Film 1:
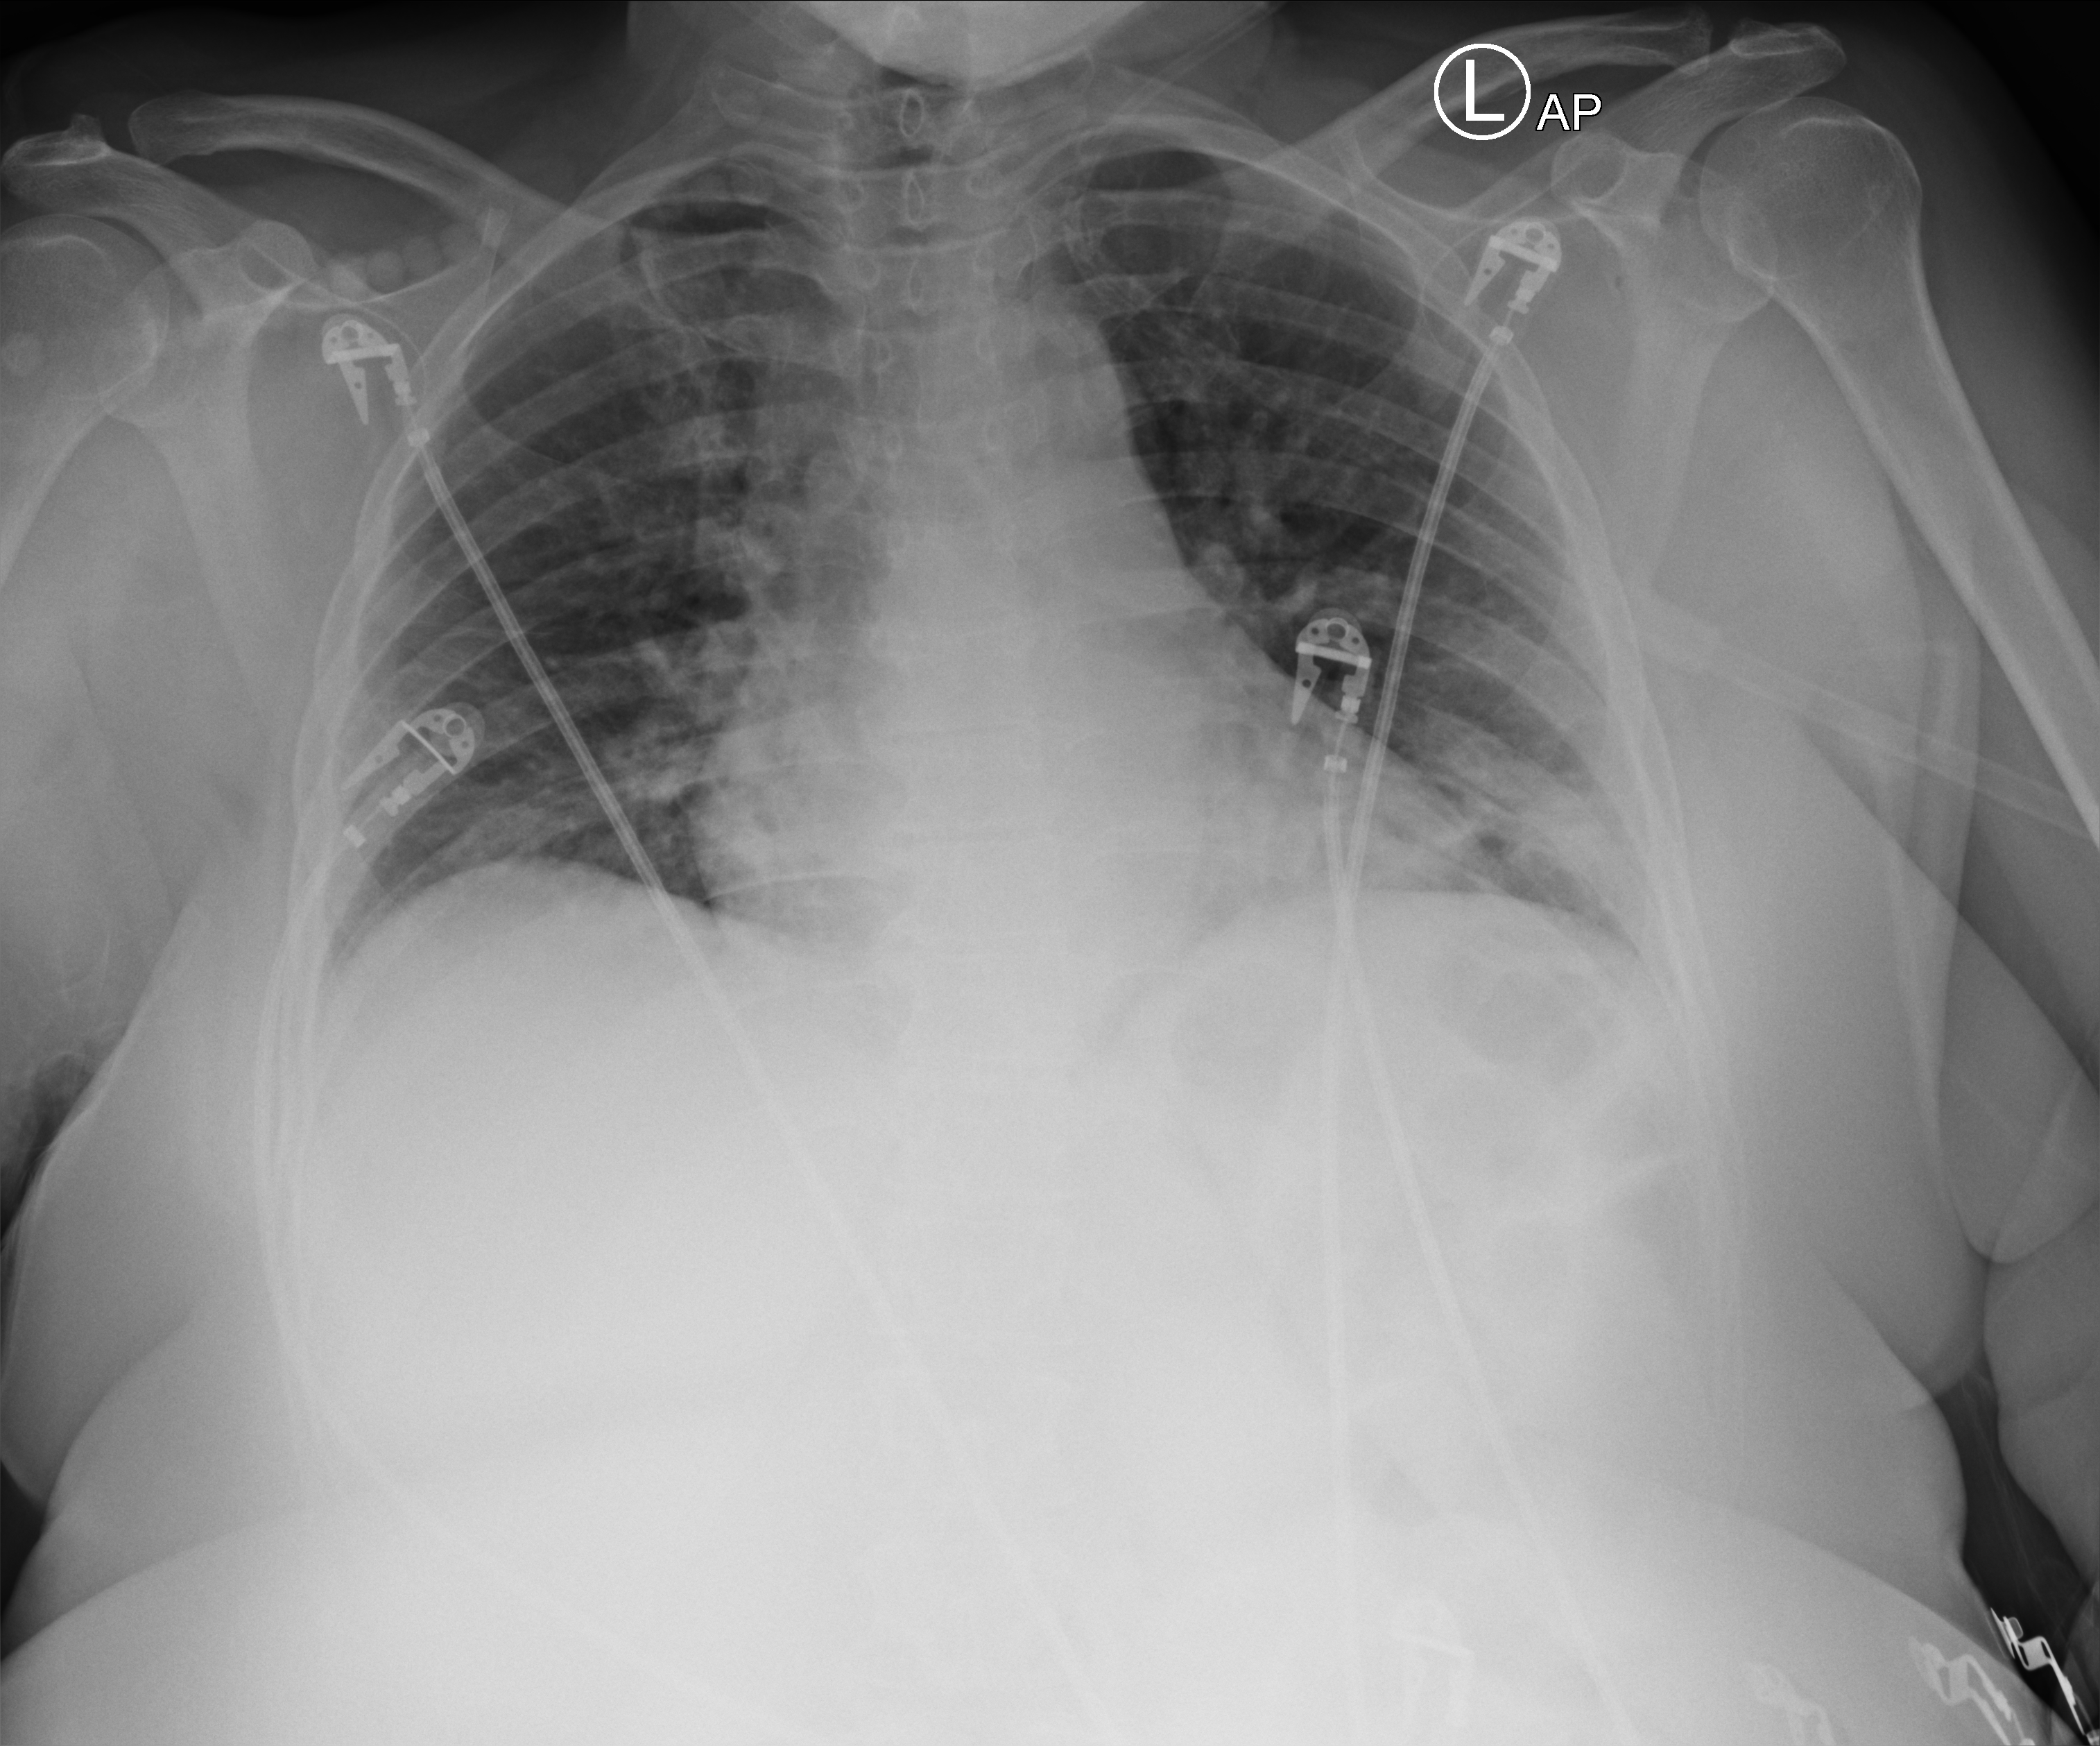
Frontal chest radiograph.
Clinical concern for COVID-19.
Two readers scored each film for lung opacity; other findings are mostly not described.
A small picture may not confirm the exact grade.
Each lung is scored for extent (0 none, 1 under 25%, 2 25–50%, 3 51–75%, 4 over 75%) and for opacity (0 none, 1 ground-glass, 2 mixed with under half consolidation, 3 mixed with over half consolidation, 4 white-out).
Reader 1: extent right 2, left 2 (total 4); opacity right 1, left 3 (total 4).
Reader 2: extent right 2, left 2 (total 4); opacity right 1, left 2 (total 3).
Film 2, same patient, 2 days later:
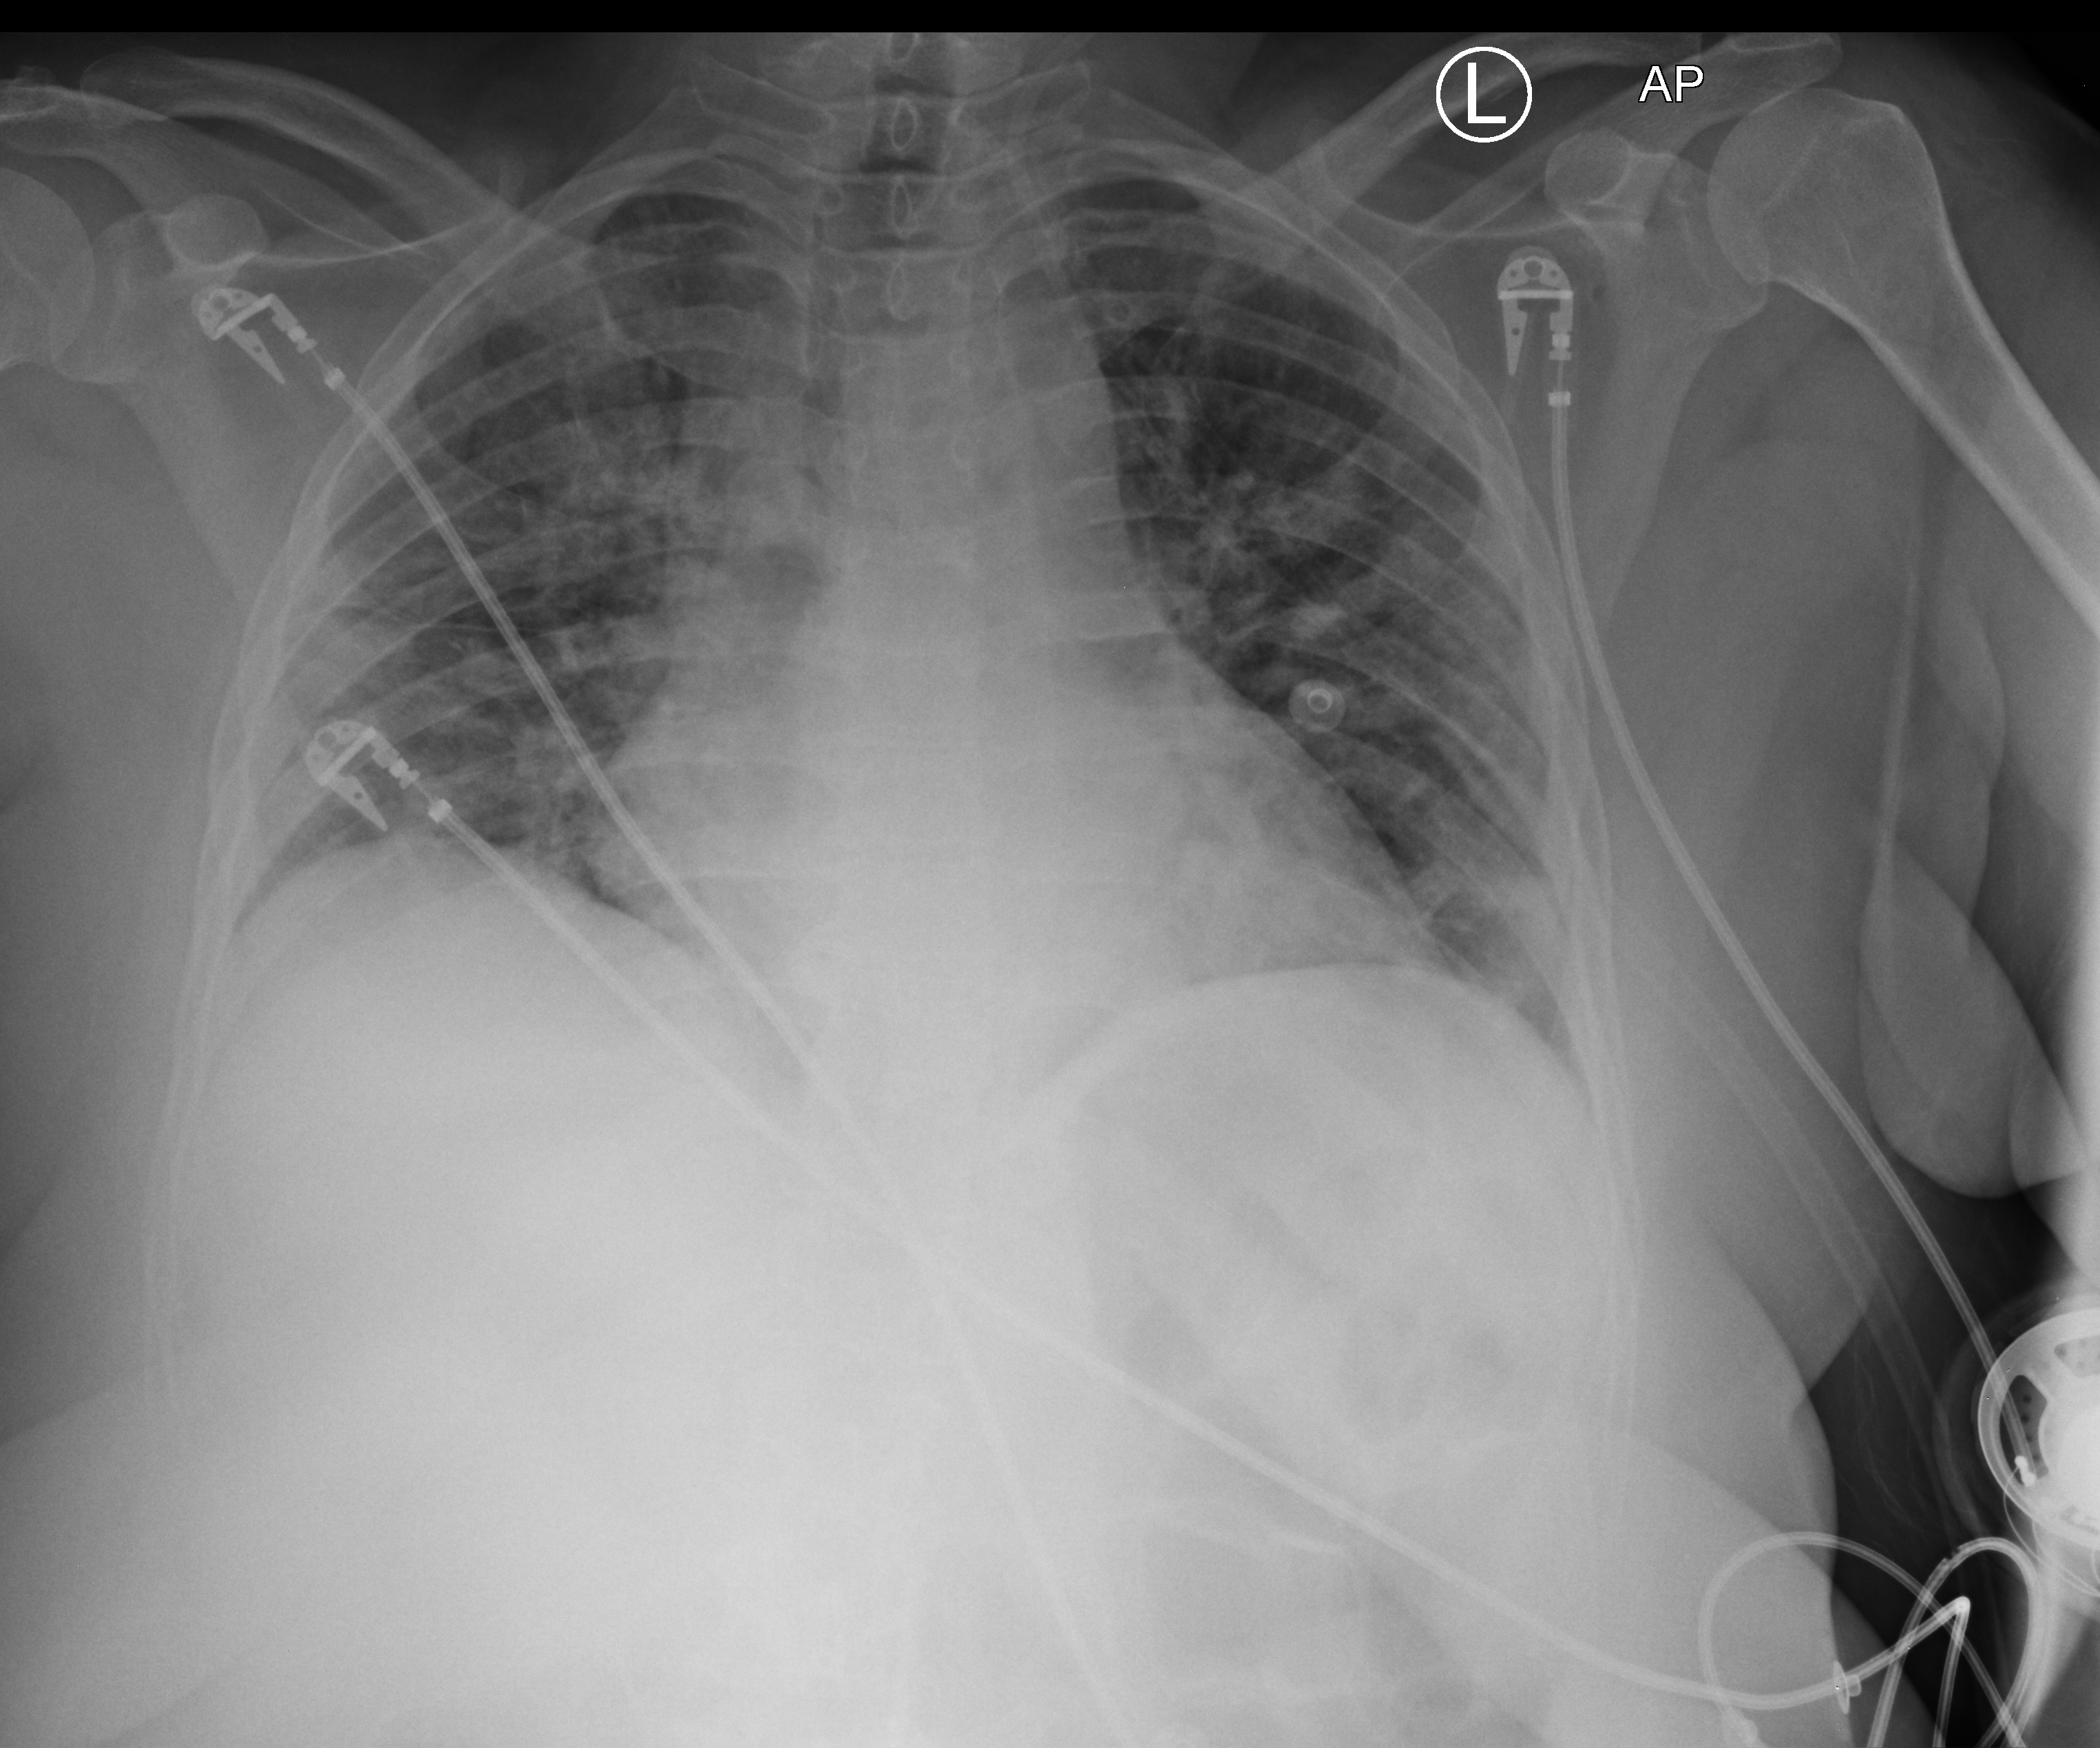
Reader 1: extent right 3, left 3 (total 6); opacity right 2, left 2 (total 4).
Reader 2: extent right 4, left 4 (total 8); opacity right 2, left 2 (total 4).
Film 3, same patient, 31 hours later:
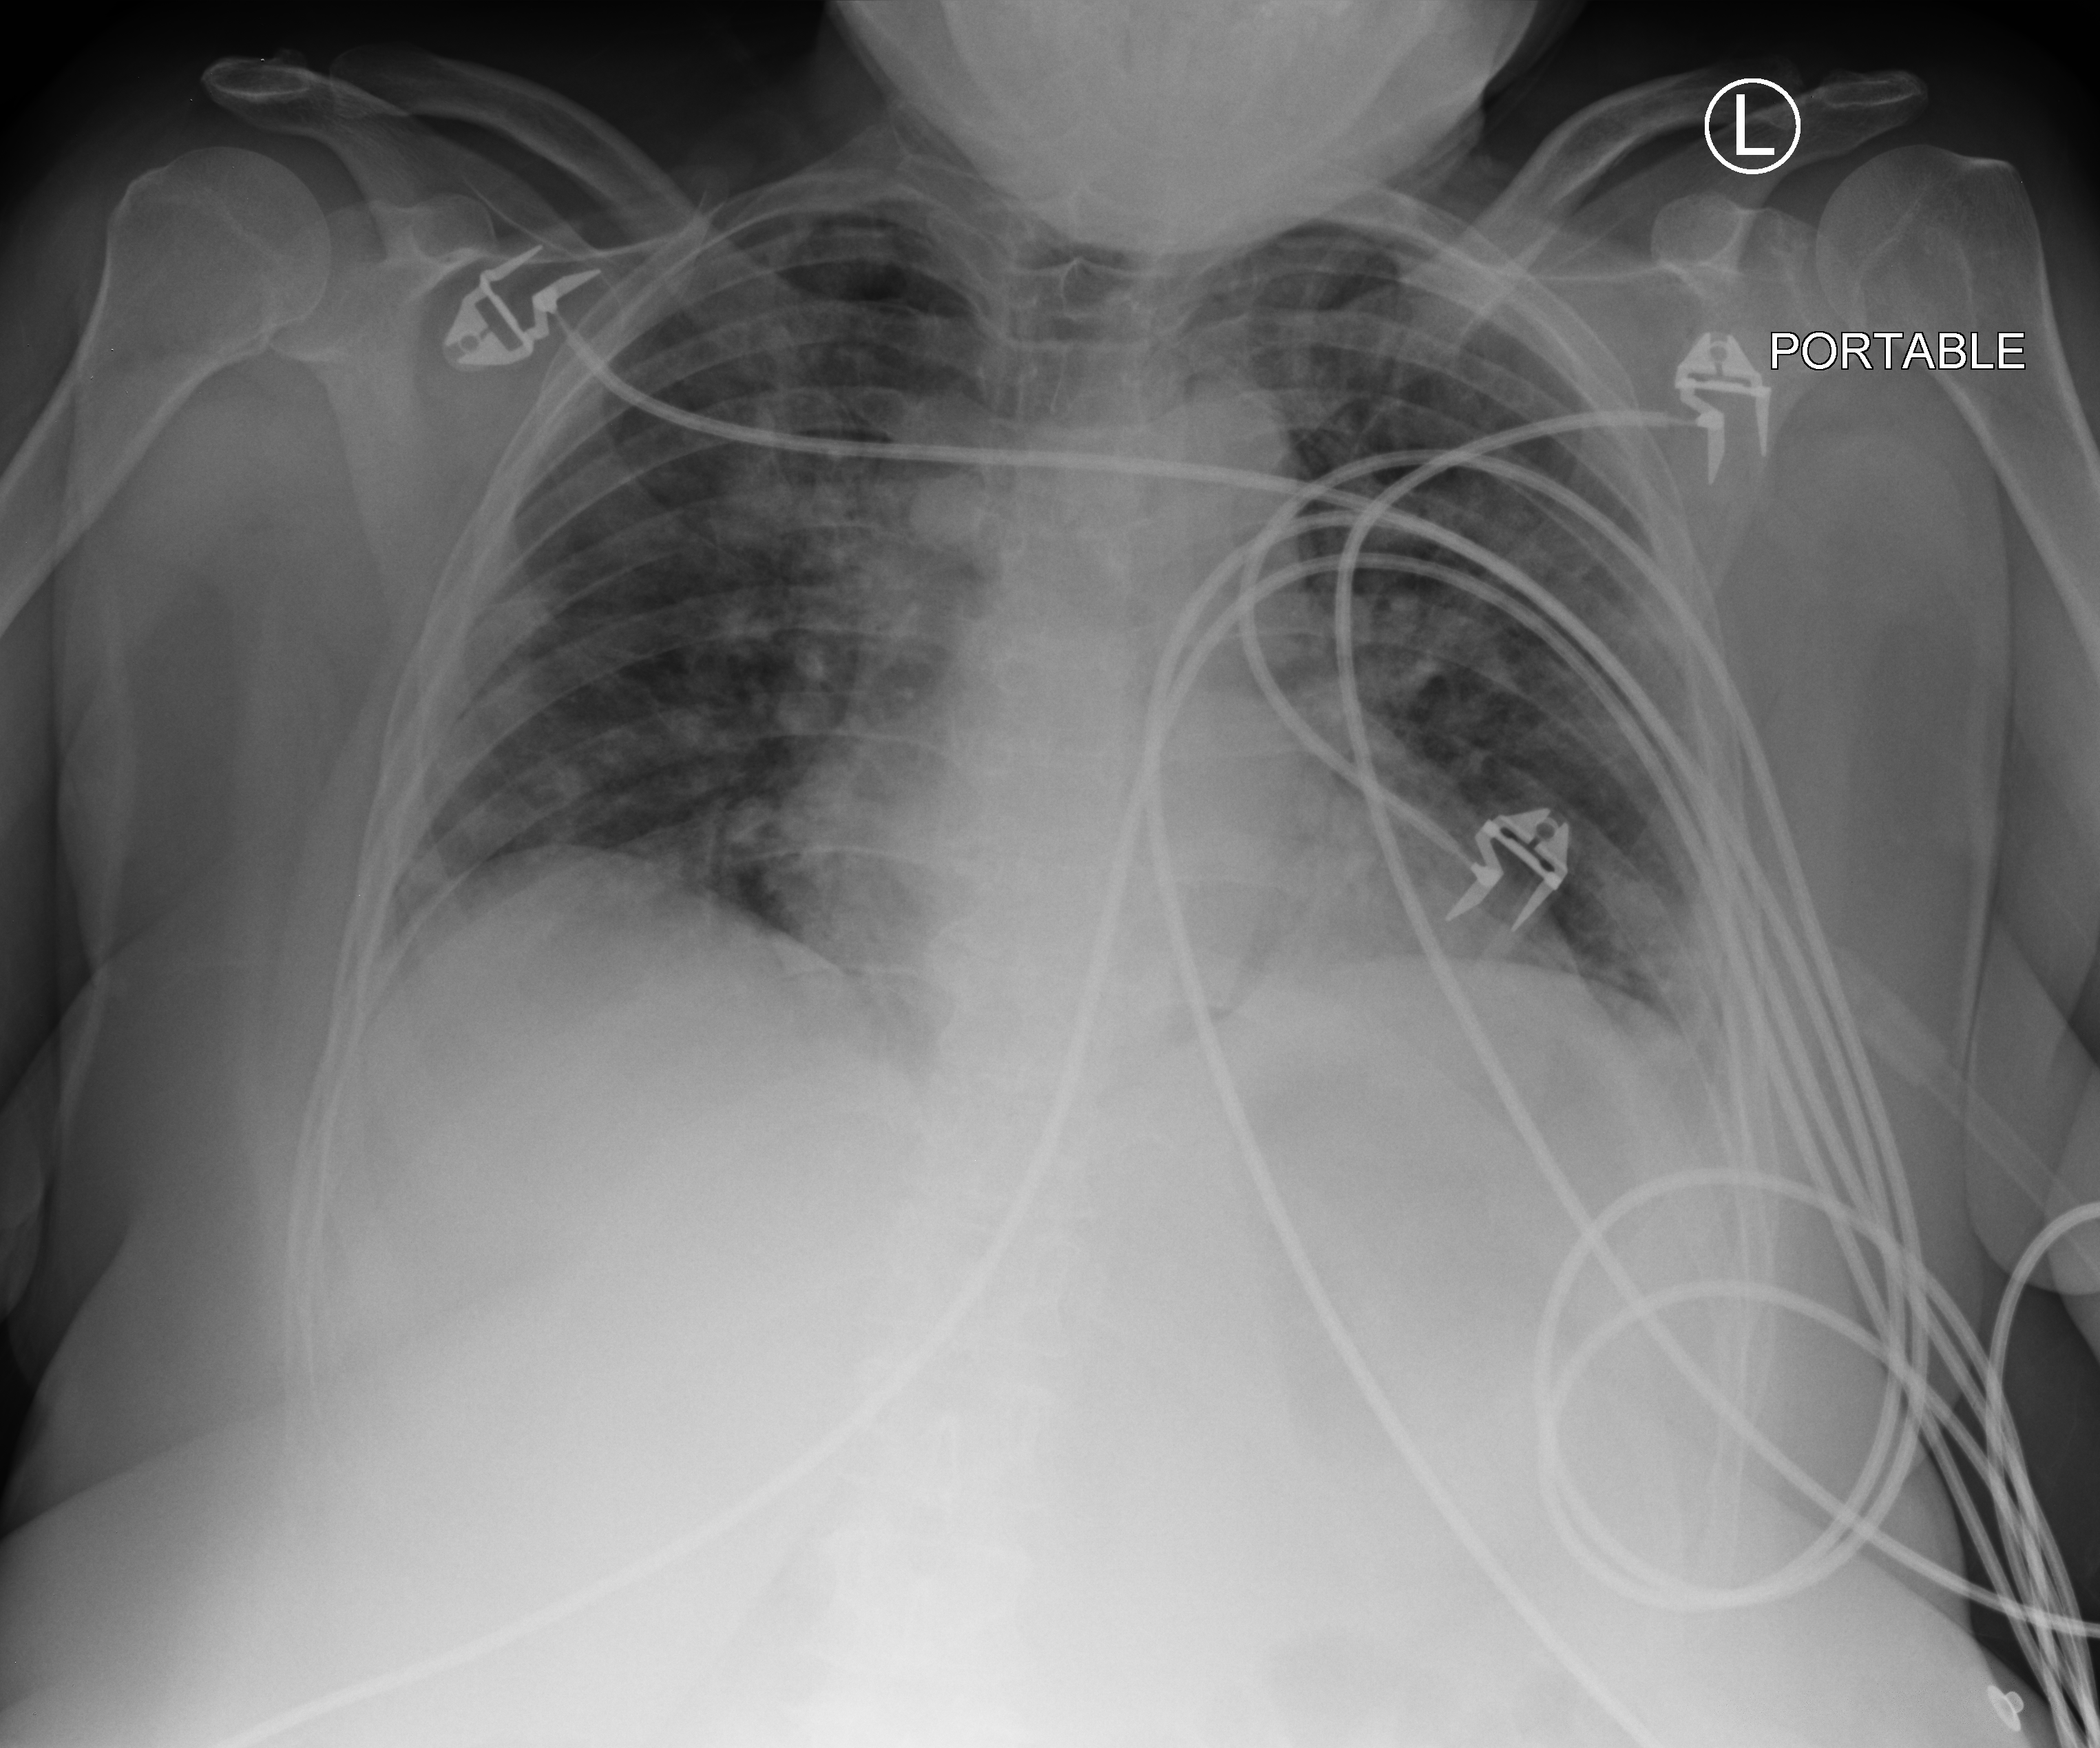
Reader 1: extent right 3, left 3 (total 6); opacity right 3, left 3 (total 6).
Reader 2: extent right 4, left 4 (total 8); opacity right 2, left 2 (total 4).
Mean total extent rose from 4 of 8 on the first film to 7 on the last.